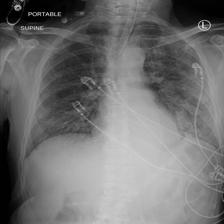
Frontal chest radiograph.
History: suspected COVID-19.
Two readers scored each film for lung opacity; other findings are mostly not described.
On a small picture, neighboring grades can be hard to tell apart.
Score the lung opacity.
Right lung: mixed opacity, mostly ground-glass, involving under 25%. Left lung: mixed opacity, mostly consolidation, involving over 75%.